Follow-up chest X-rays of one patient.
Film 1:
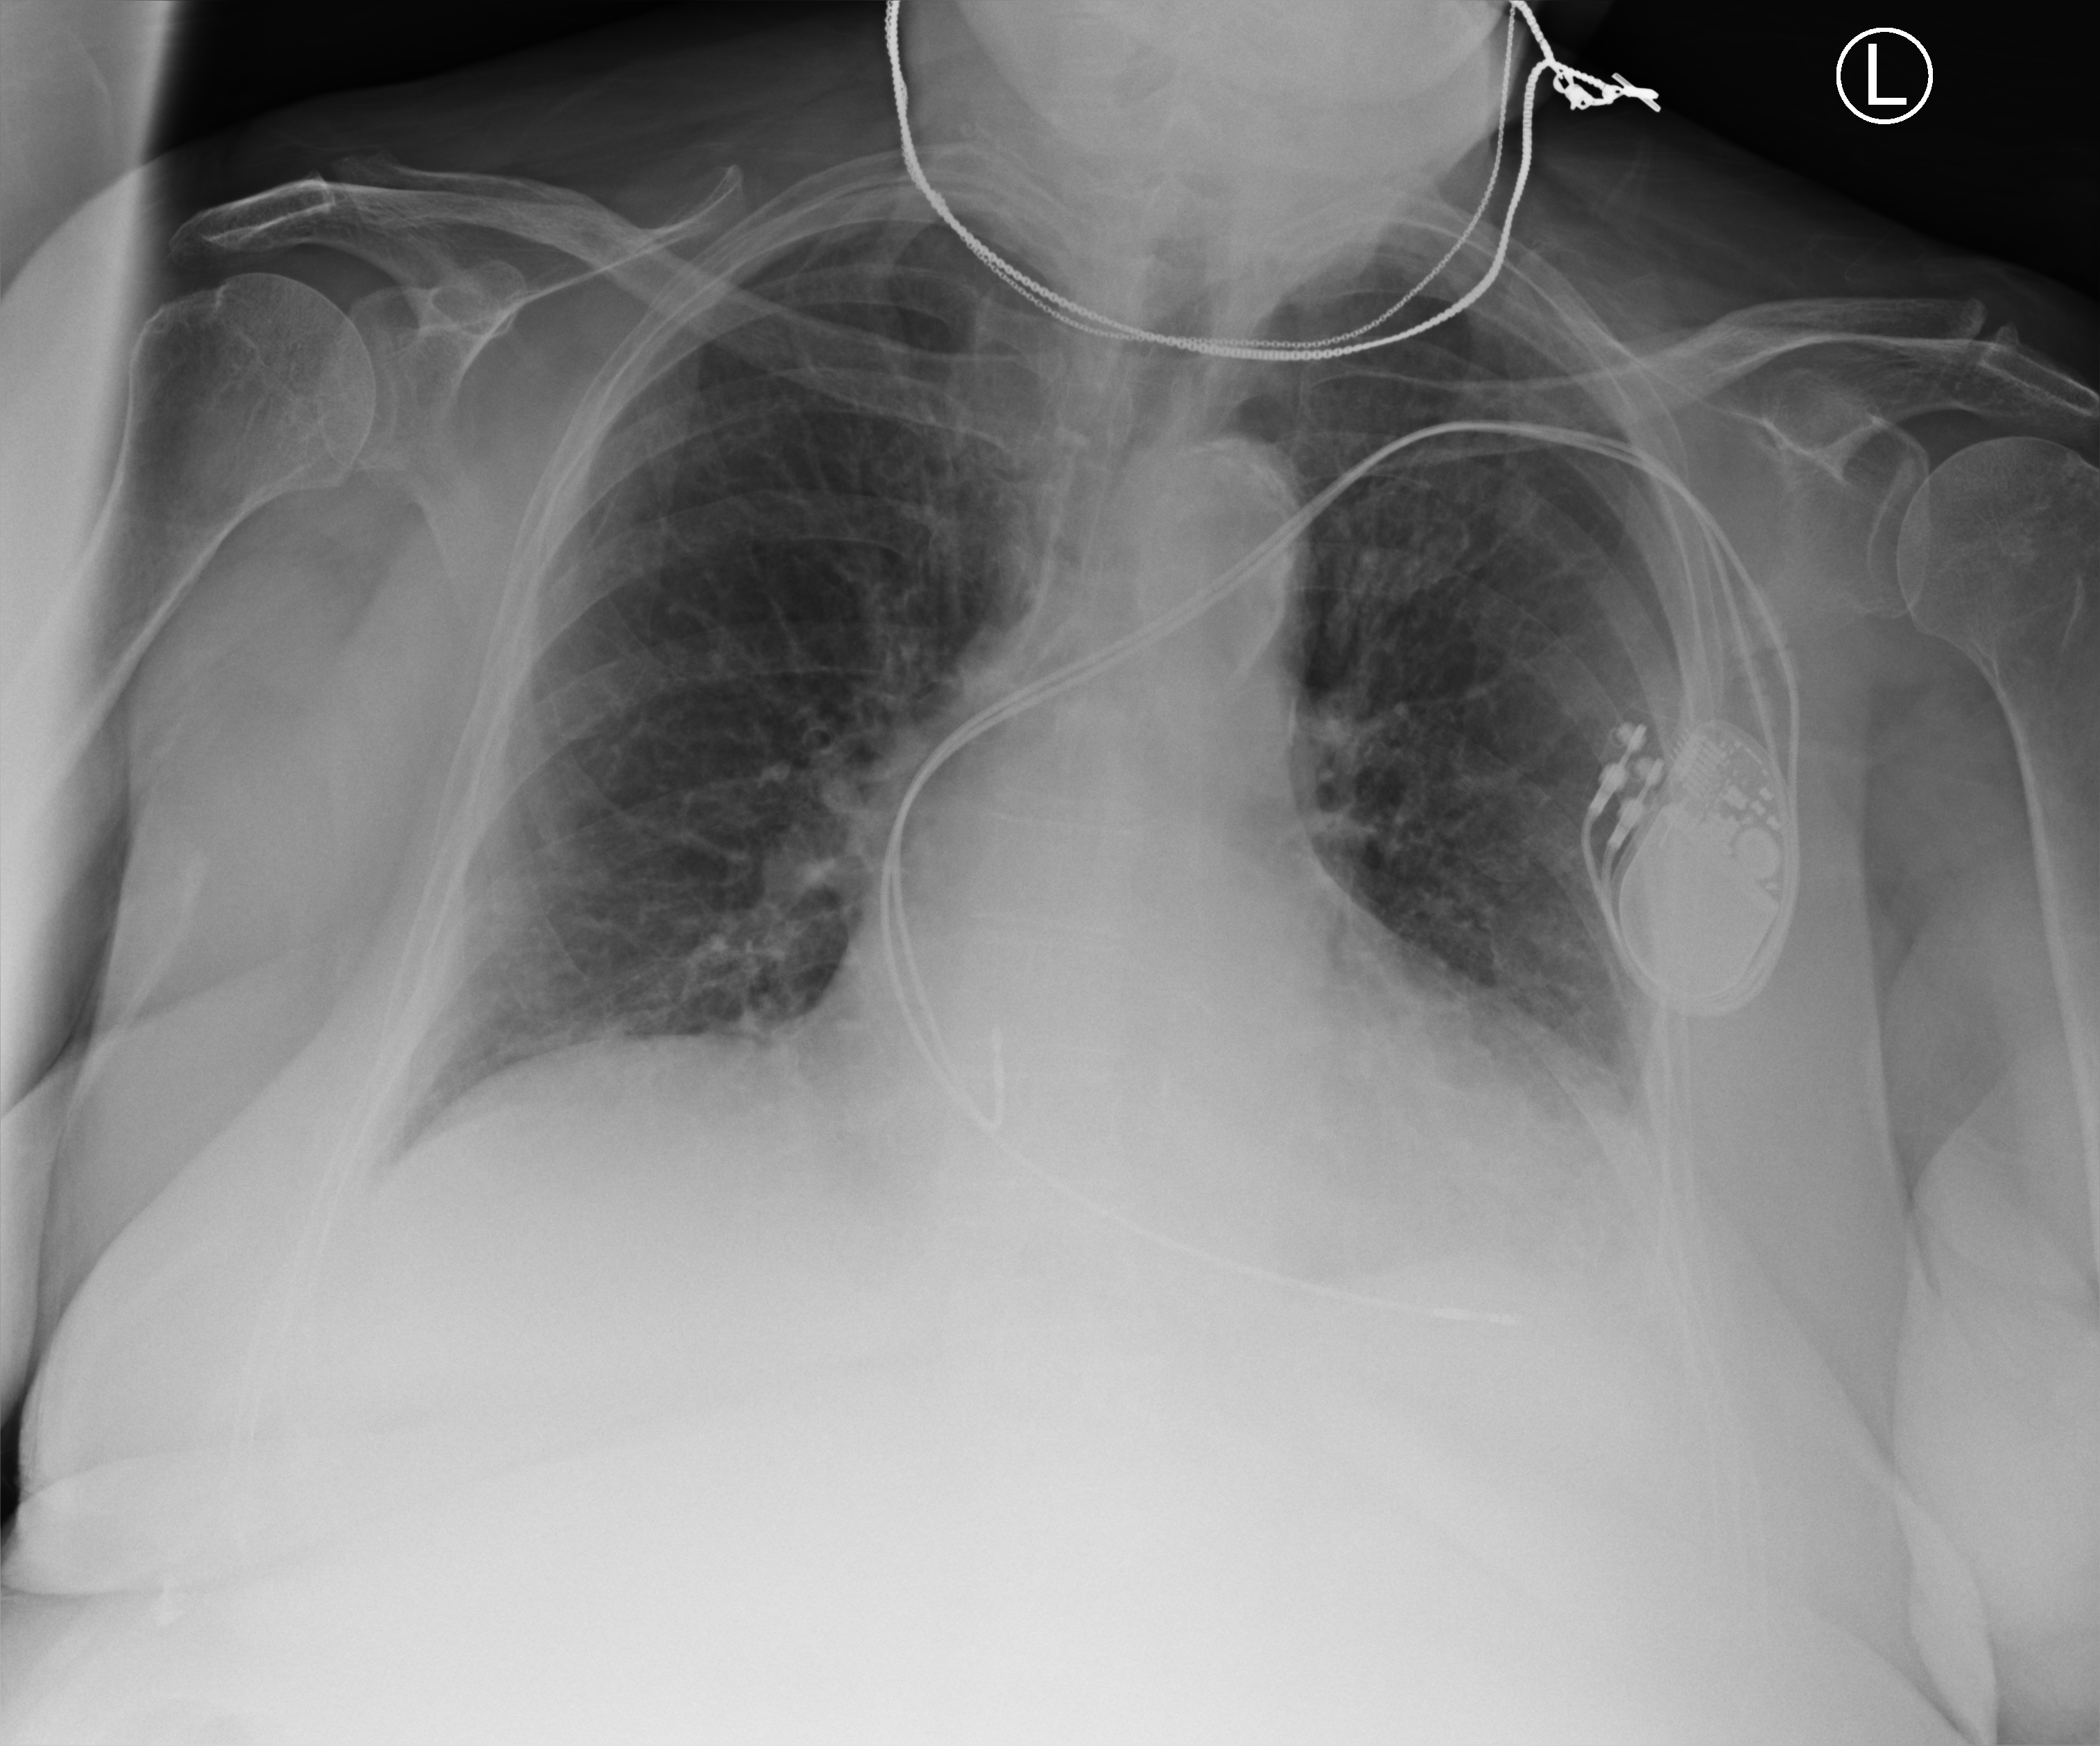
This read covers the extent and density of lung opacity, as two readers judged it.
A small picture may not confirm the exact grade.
Right lung: clear. Left lung: clear to one reader; ground-glass opacity involving under 25% to the other.
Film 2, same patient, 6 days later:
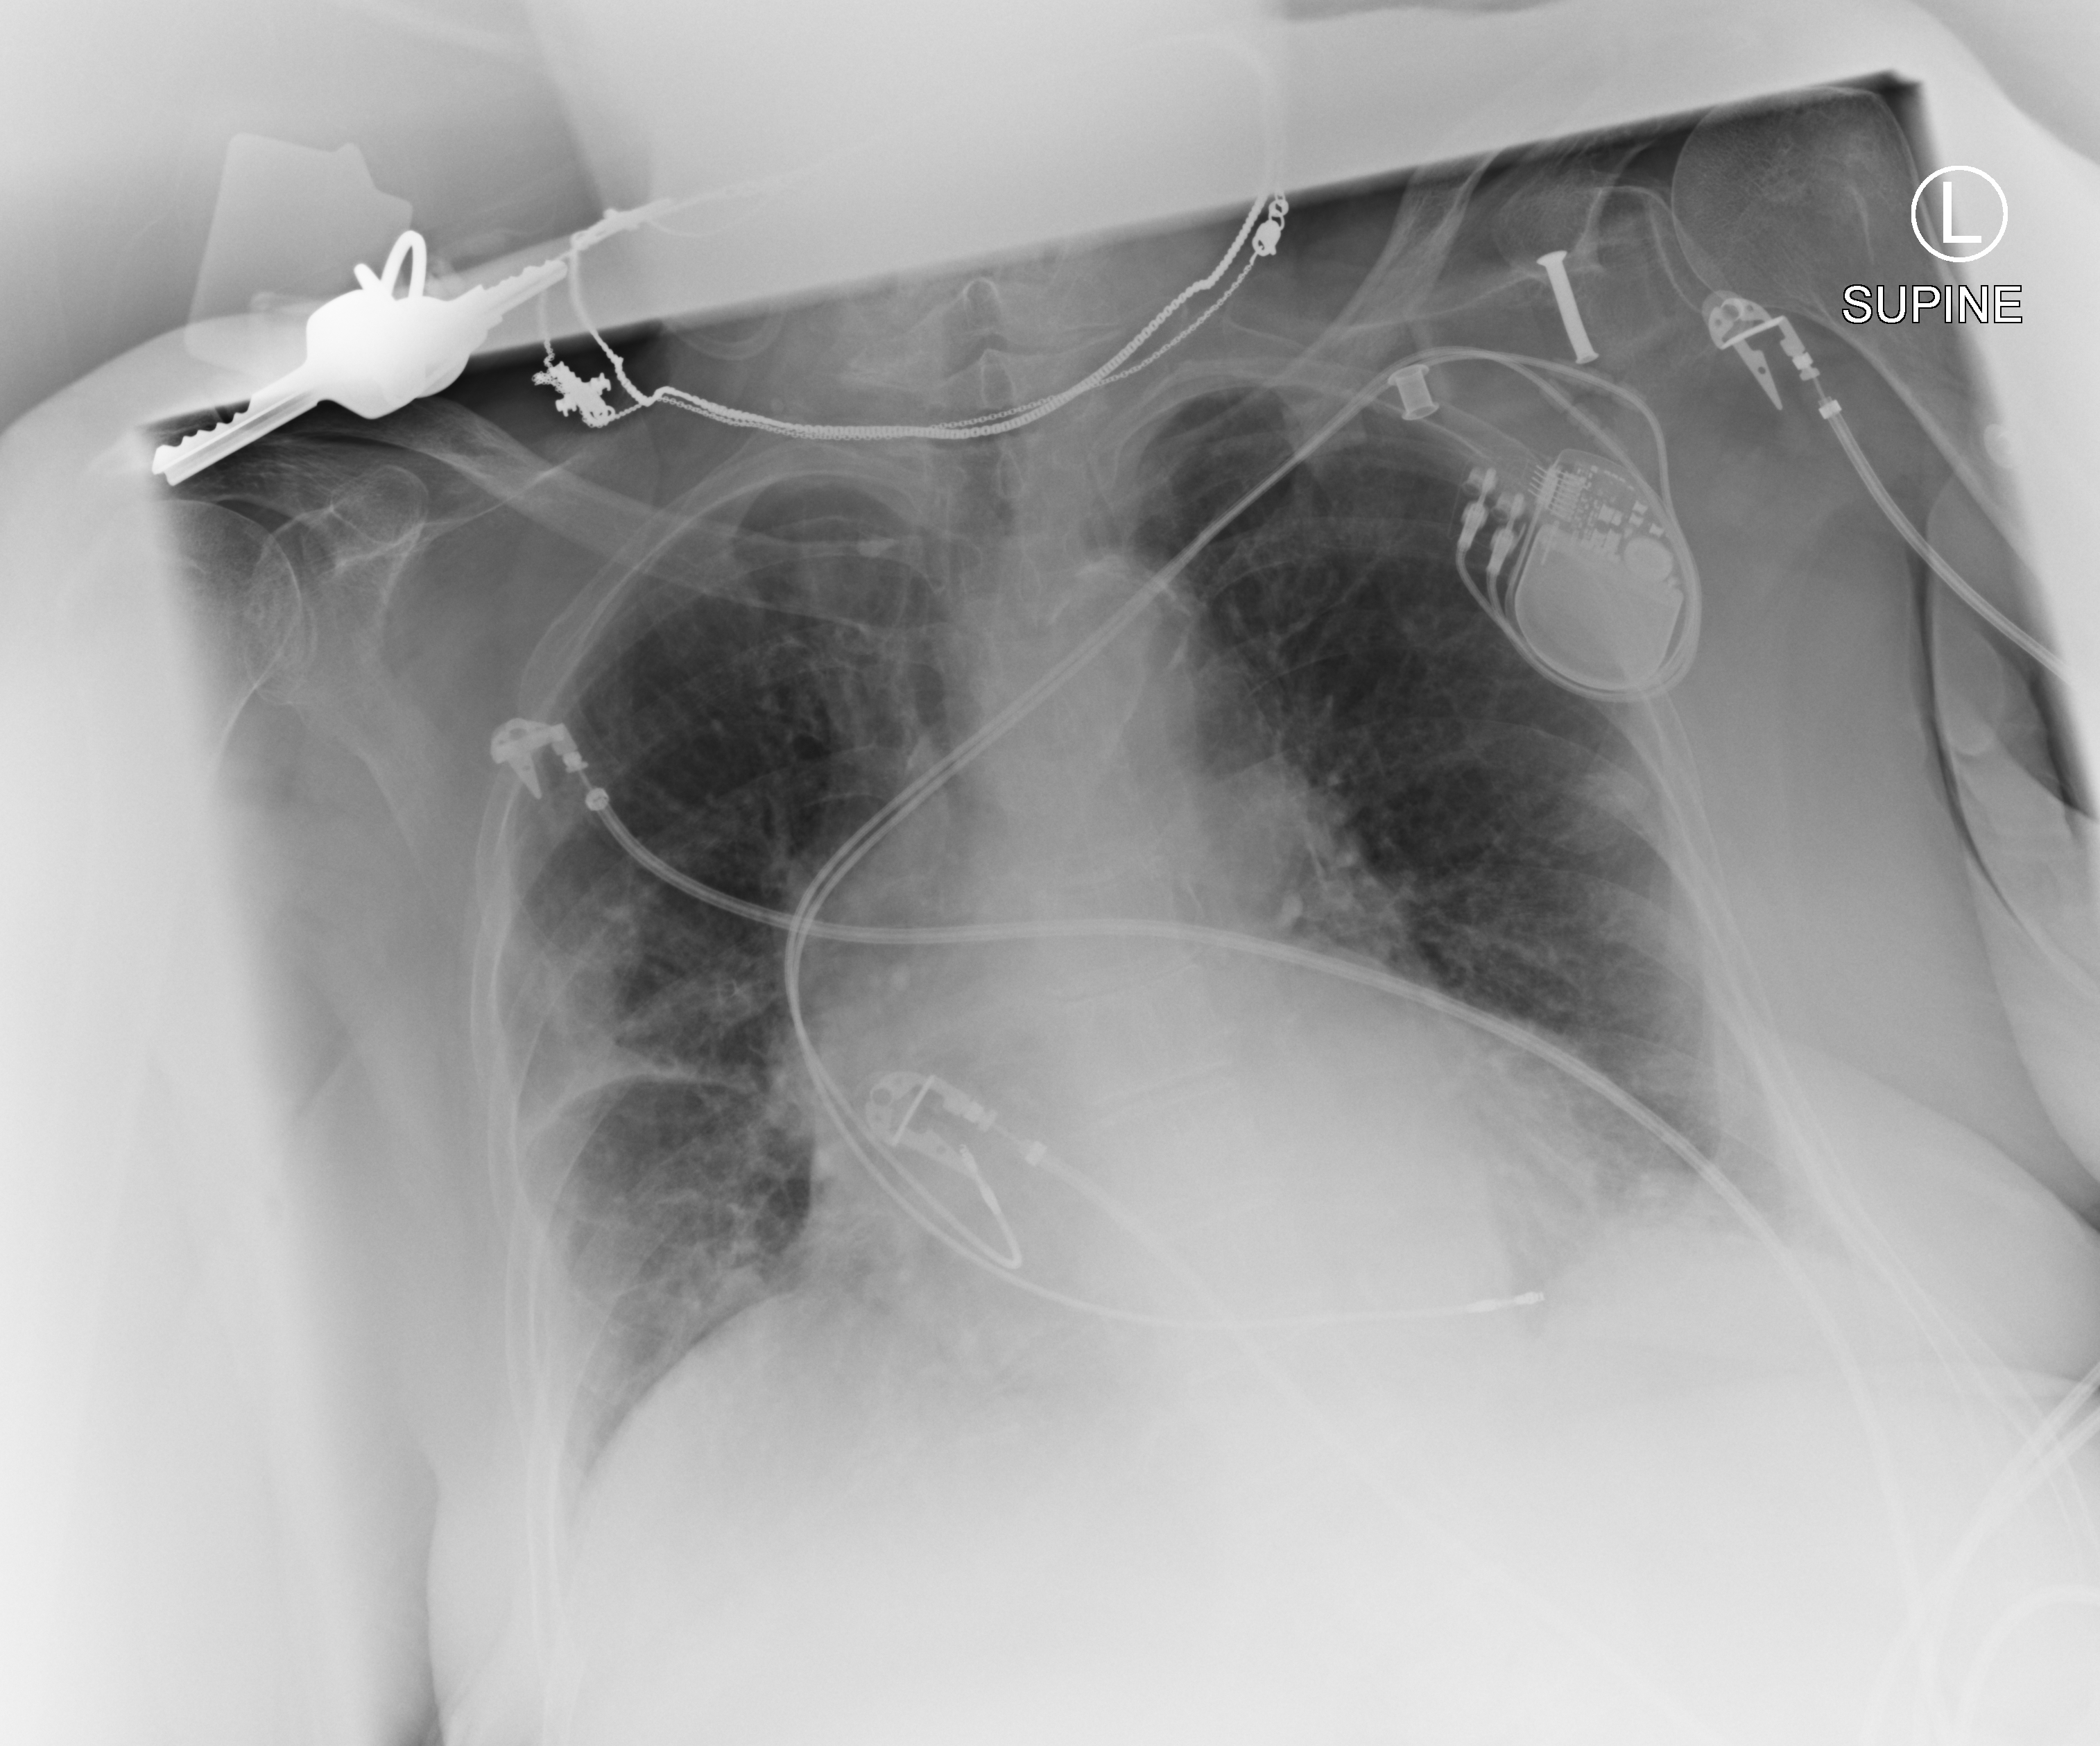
Right lung: mixed opacity, mostly ground-glass, involving 25–50%. Left lung: mixed opacity, mostly ground-glass, involving up to 50% (readers differ).
Mean total extent rose from 0.5 of 8 on the first film to 3.5 on the last.